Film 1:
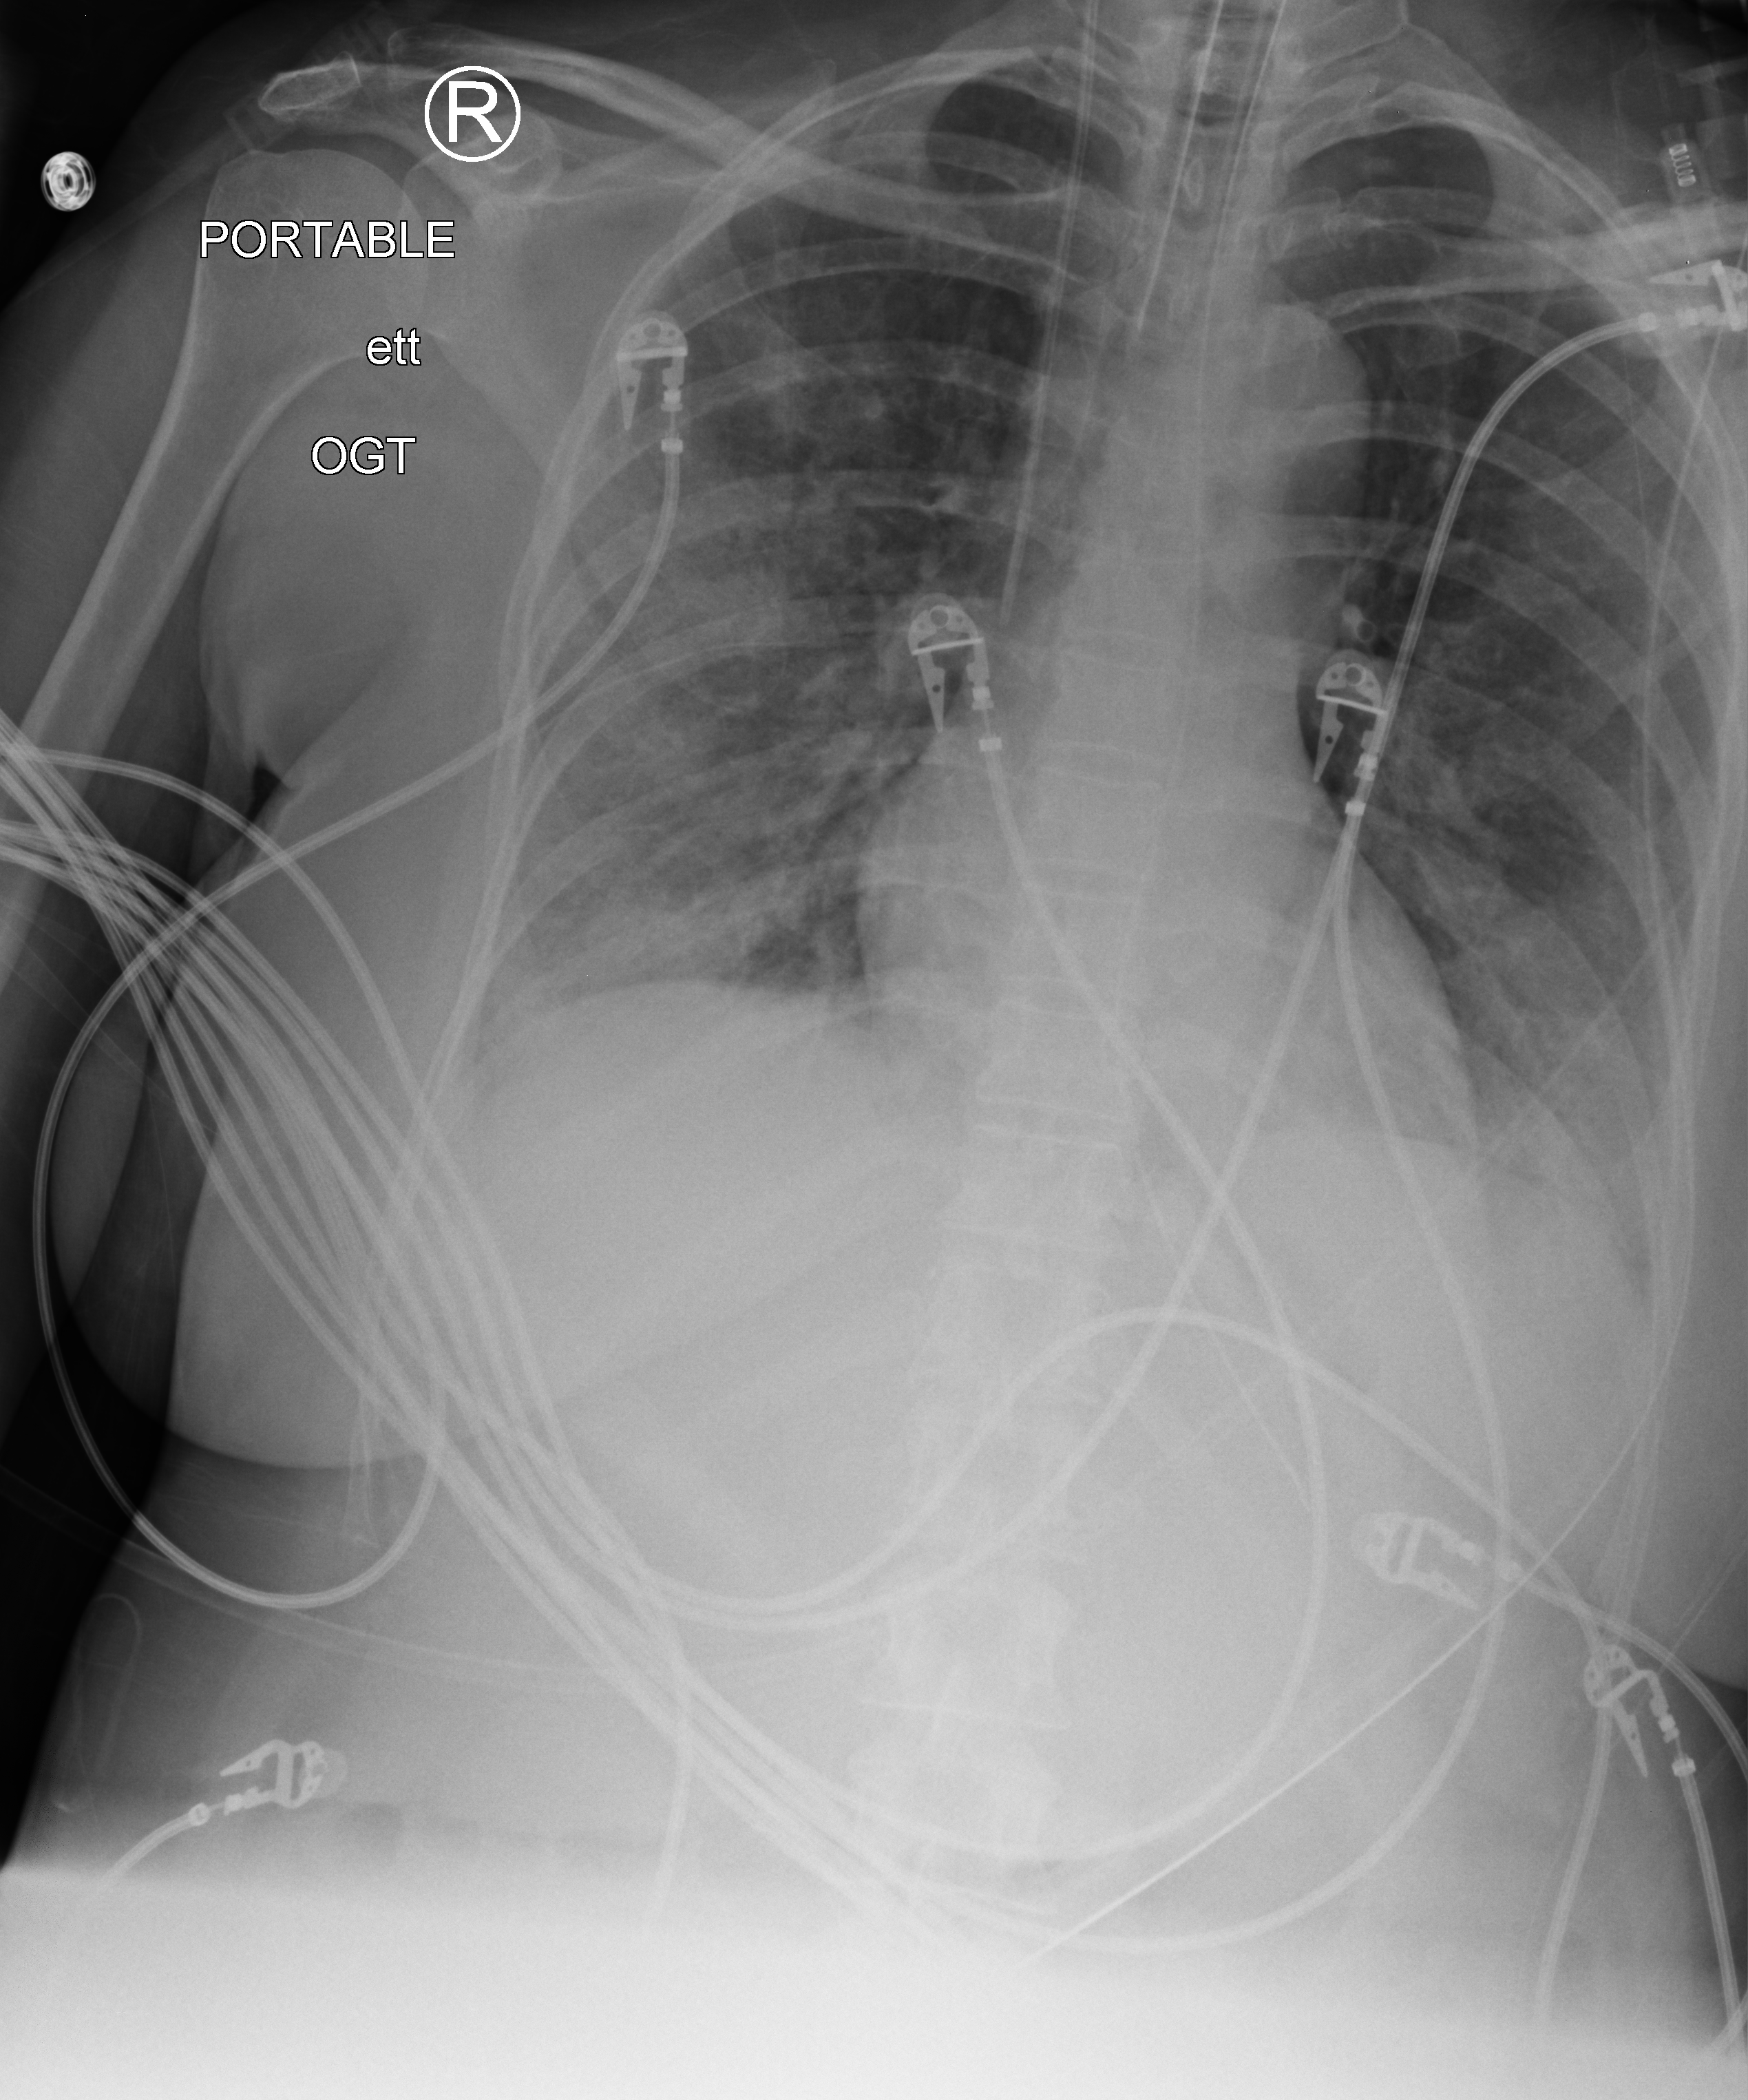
Chest X-ray, frontal view.
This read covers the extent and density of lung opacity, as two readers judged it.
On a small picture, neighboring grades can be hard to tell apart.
Right lung: mixed opacity, mostly ground-glass, involving 51–75%. Left lung: one reader saw ground-glass opacity, involving 25–50%; the other saw mixed opacity, mostly ground-glass, involving 25–50%.
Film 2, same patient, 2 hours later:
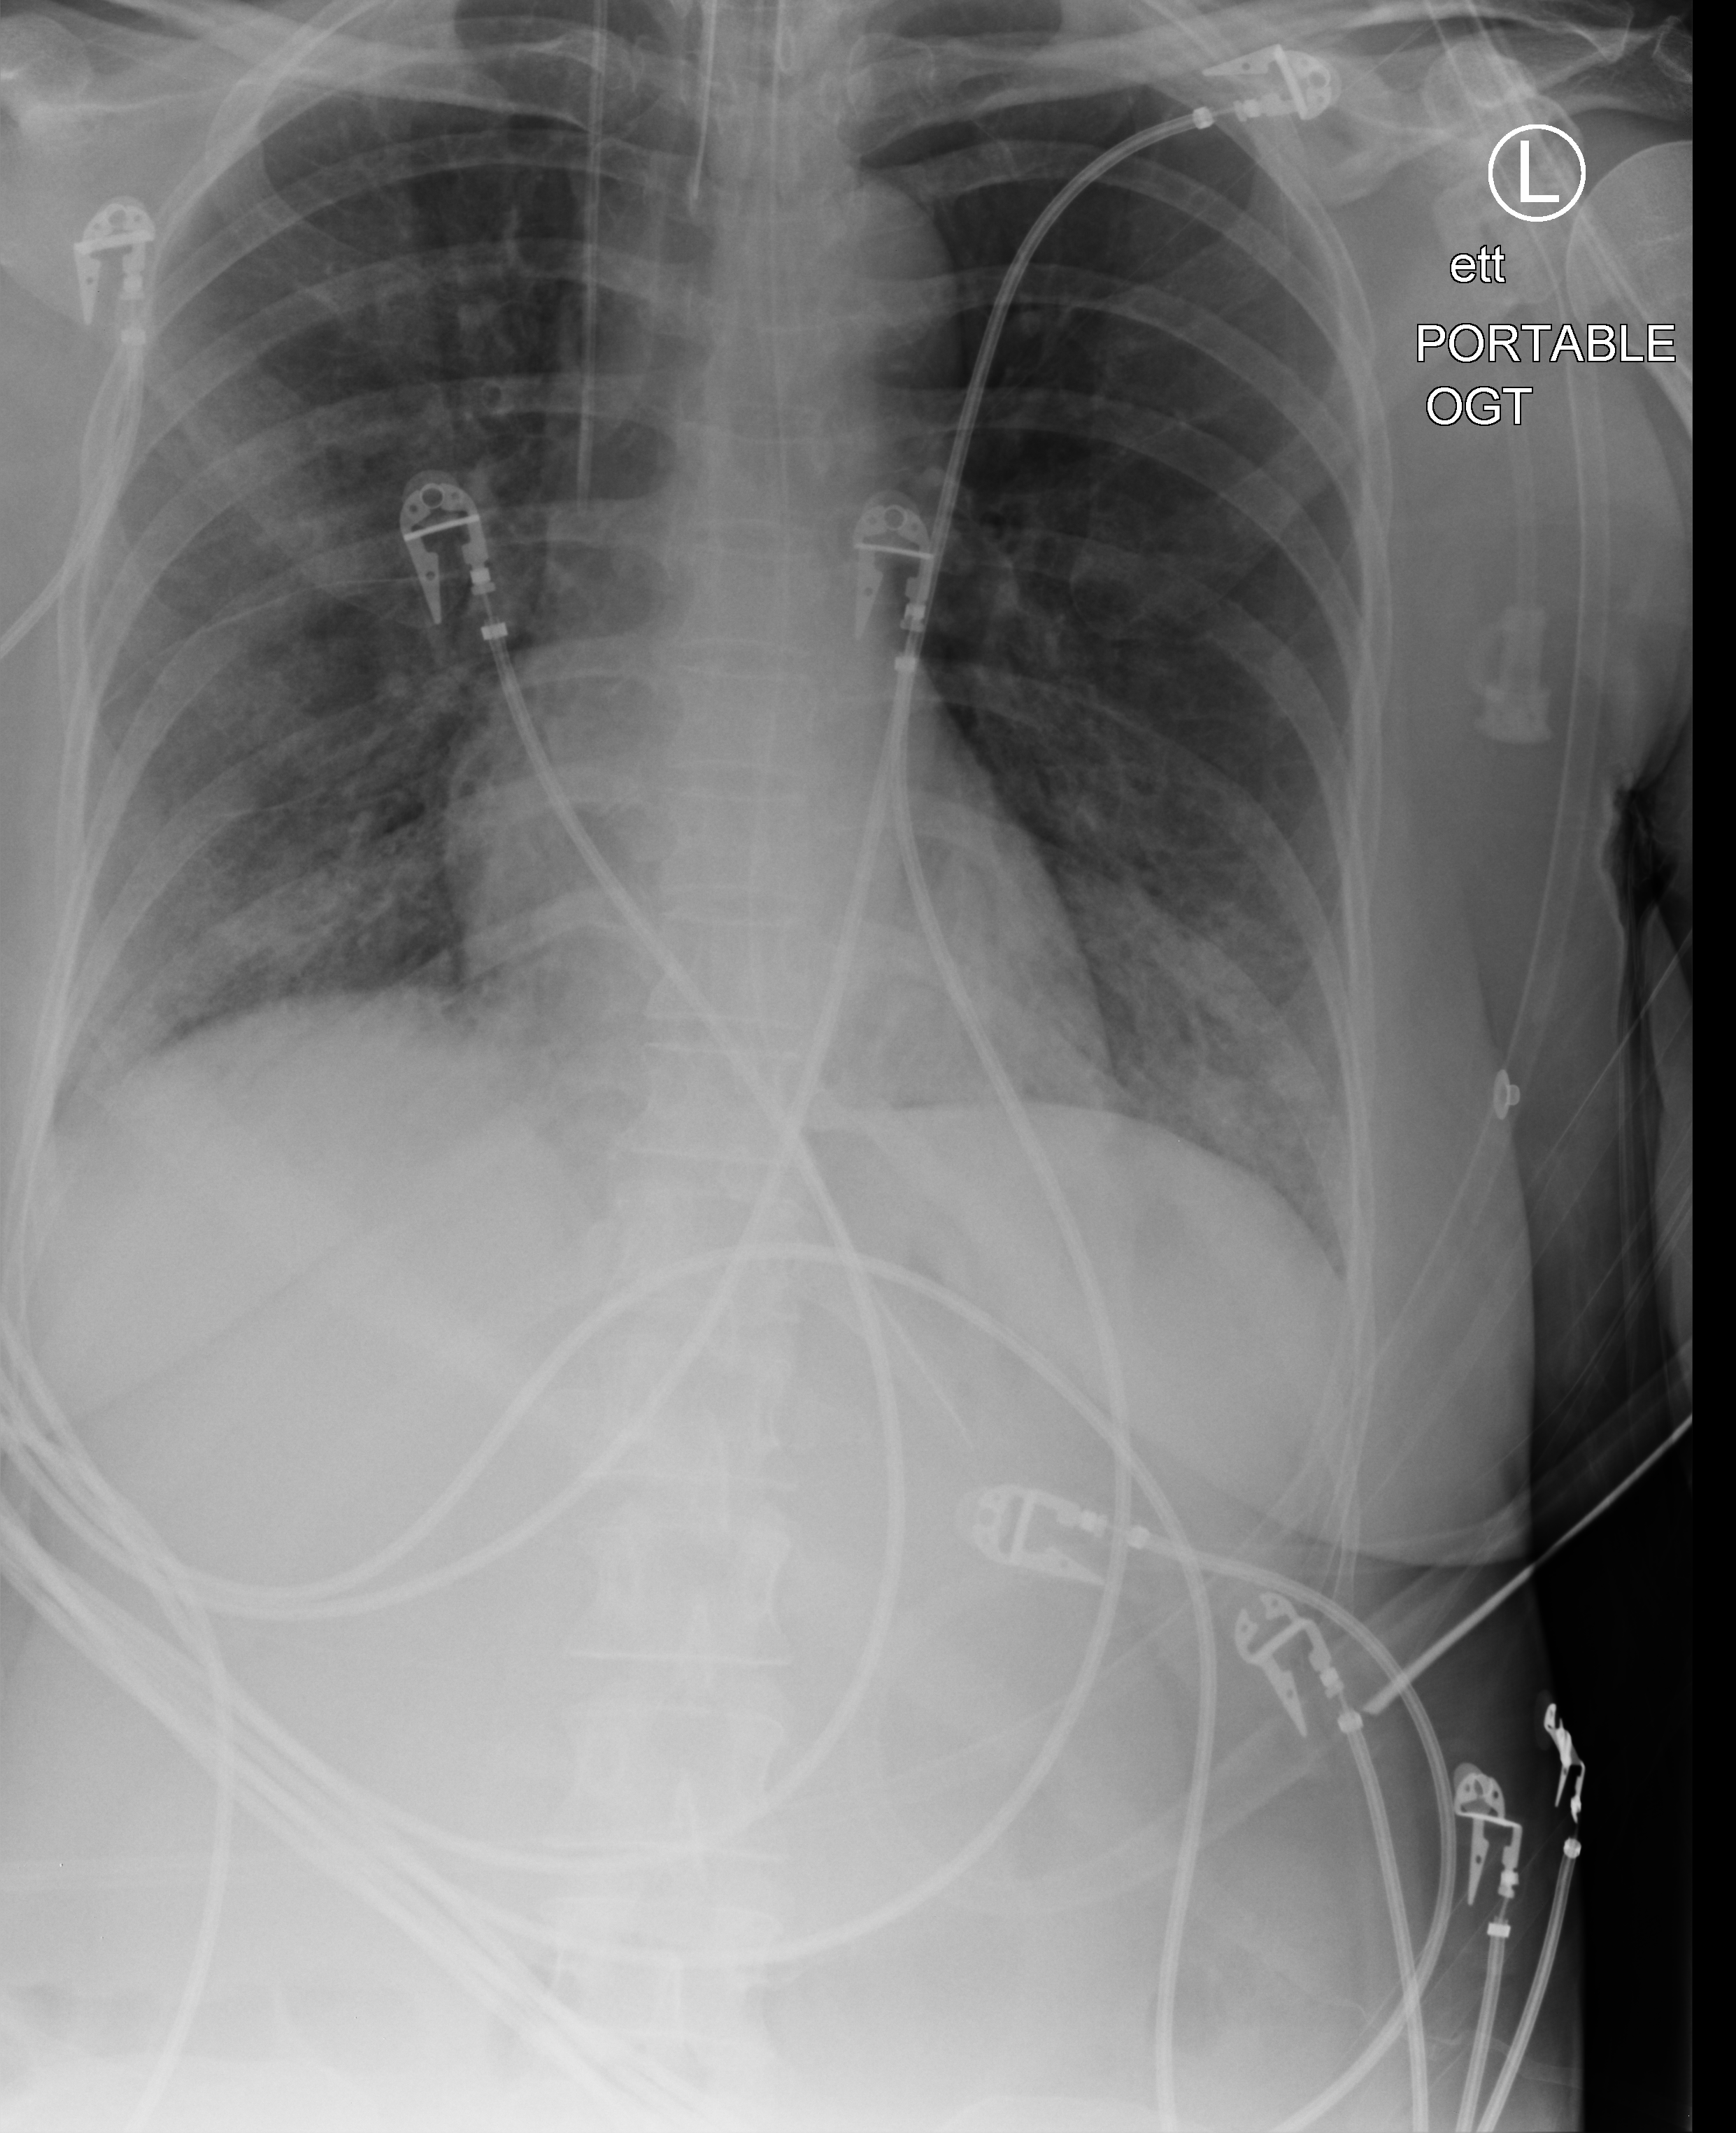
Right lung: ground-glass opacity, involving 51–75%. Left lung: ground-glass opacity, involving up to 50% (readers differ).
From the first film to the last, mean total extent fell from 5 to 4.5 of 8.